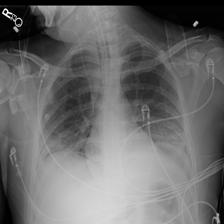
Frontal chest film.
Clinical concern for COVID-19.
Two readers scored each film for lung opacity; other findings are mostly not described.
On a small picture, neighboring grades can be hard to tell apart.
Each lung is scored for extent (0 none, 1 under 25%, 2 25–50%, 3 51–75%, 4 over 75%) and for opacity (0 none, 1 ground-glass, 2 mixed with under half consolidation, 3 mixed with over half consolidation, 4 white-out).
Reader 1: extent right 1, left 1 (total 2); opacity right 1, left 1 (total 2).
Reader 2: extent right 1, left 1 (total 2); opacity right 1, left 2 (total 3).